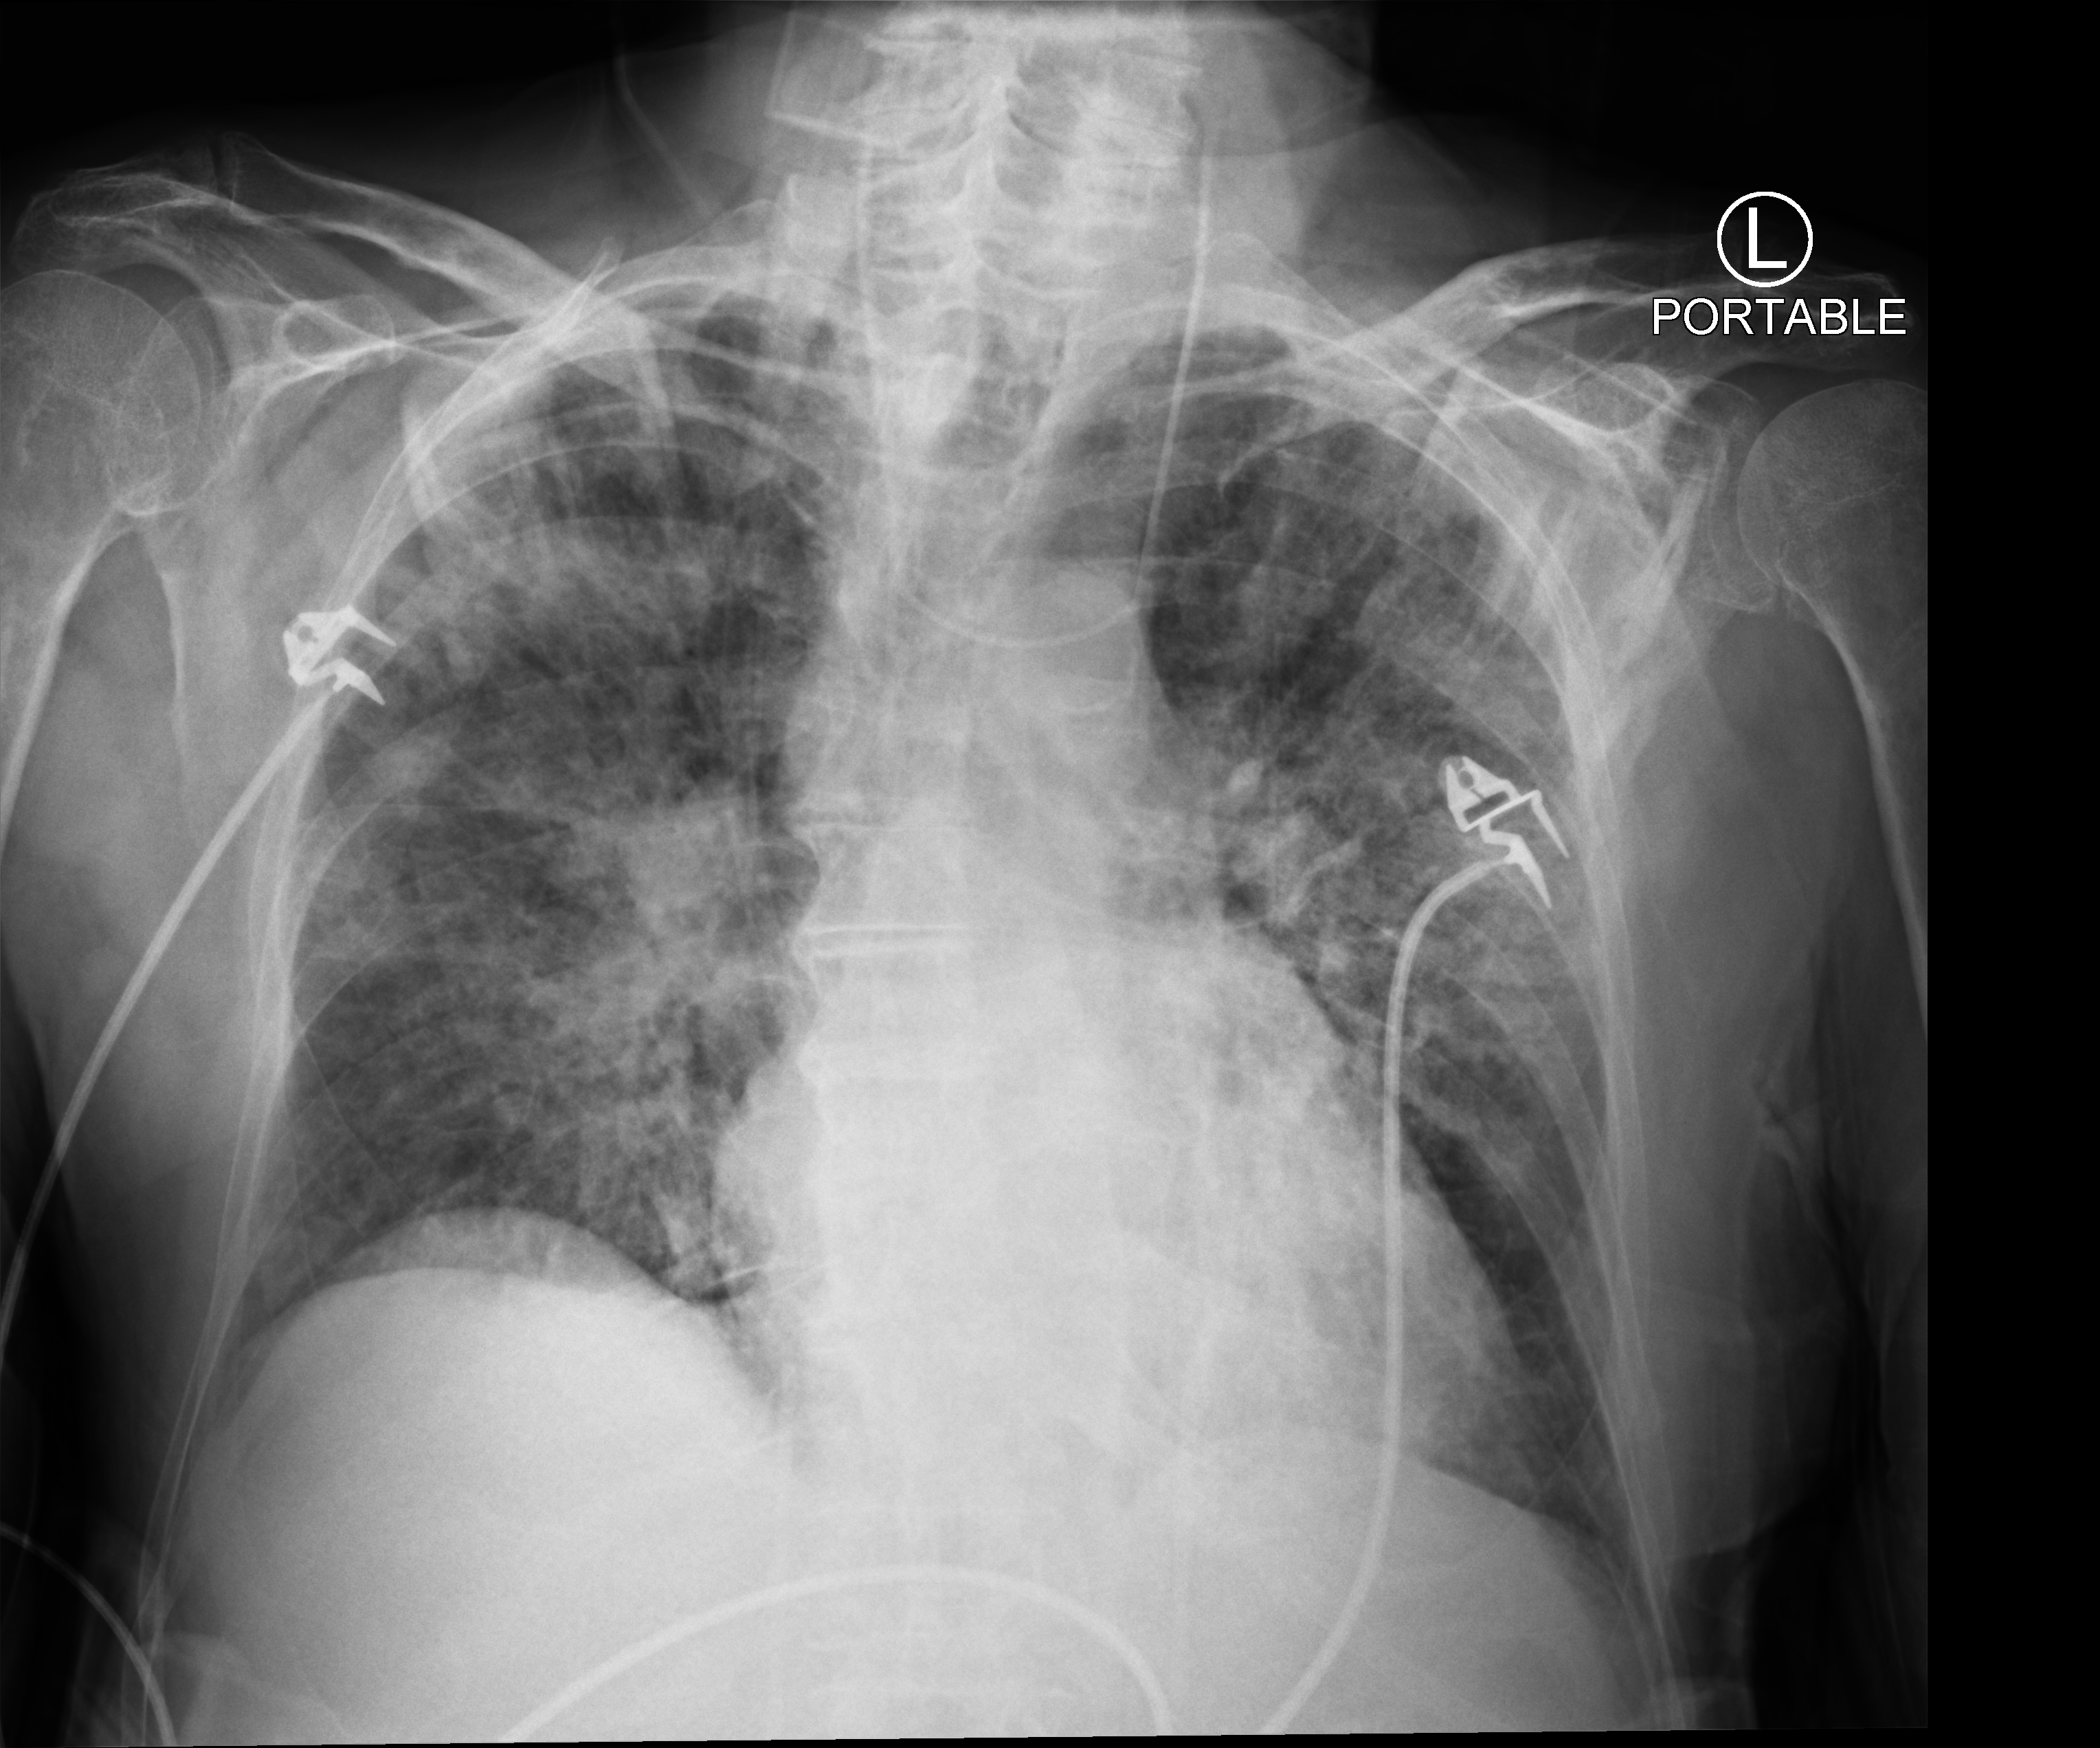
Frontal chest film.
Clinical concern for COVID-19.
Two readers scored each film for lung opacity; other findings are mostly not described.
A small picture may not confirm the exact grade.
Right lung: mixed opacity, mostly ground-glass, involving over 75%. Left lung: one reader saw ground-glass opacity, involving over 75%; the other saw mixed opacity, mostly ground-glass, involving 51–75%.